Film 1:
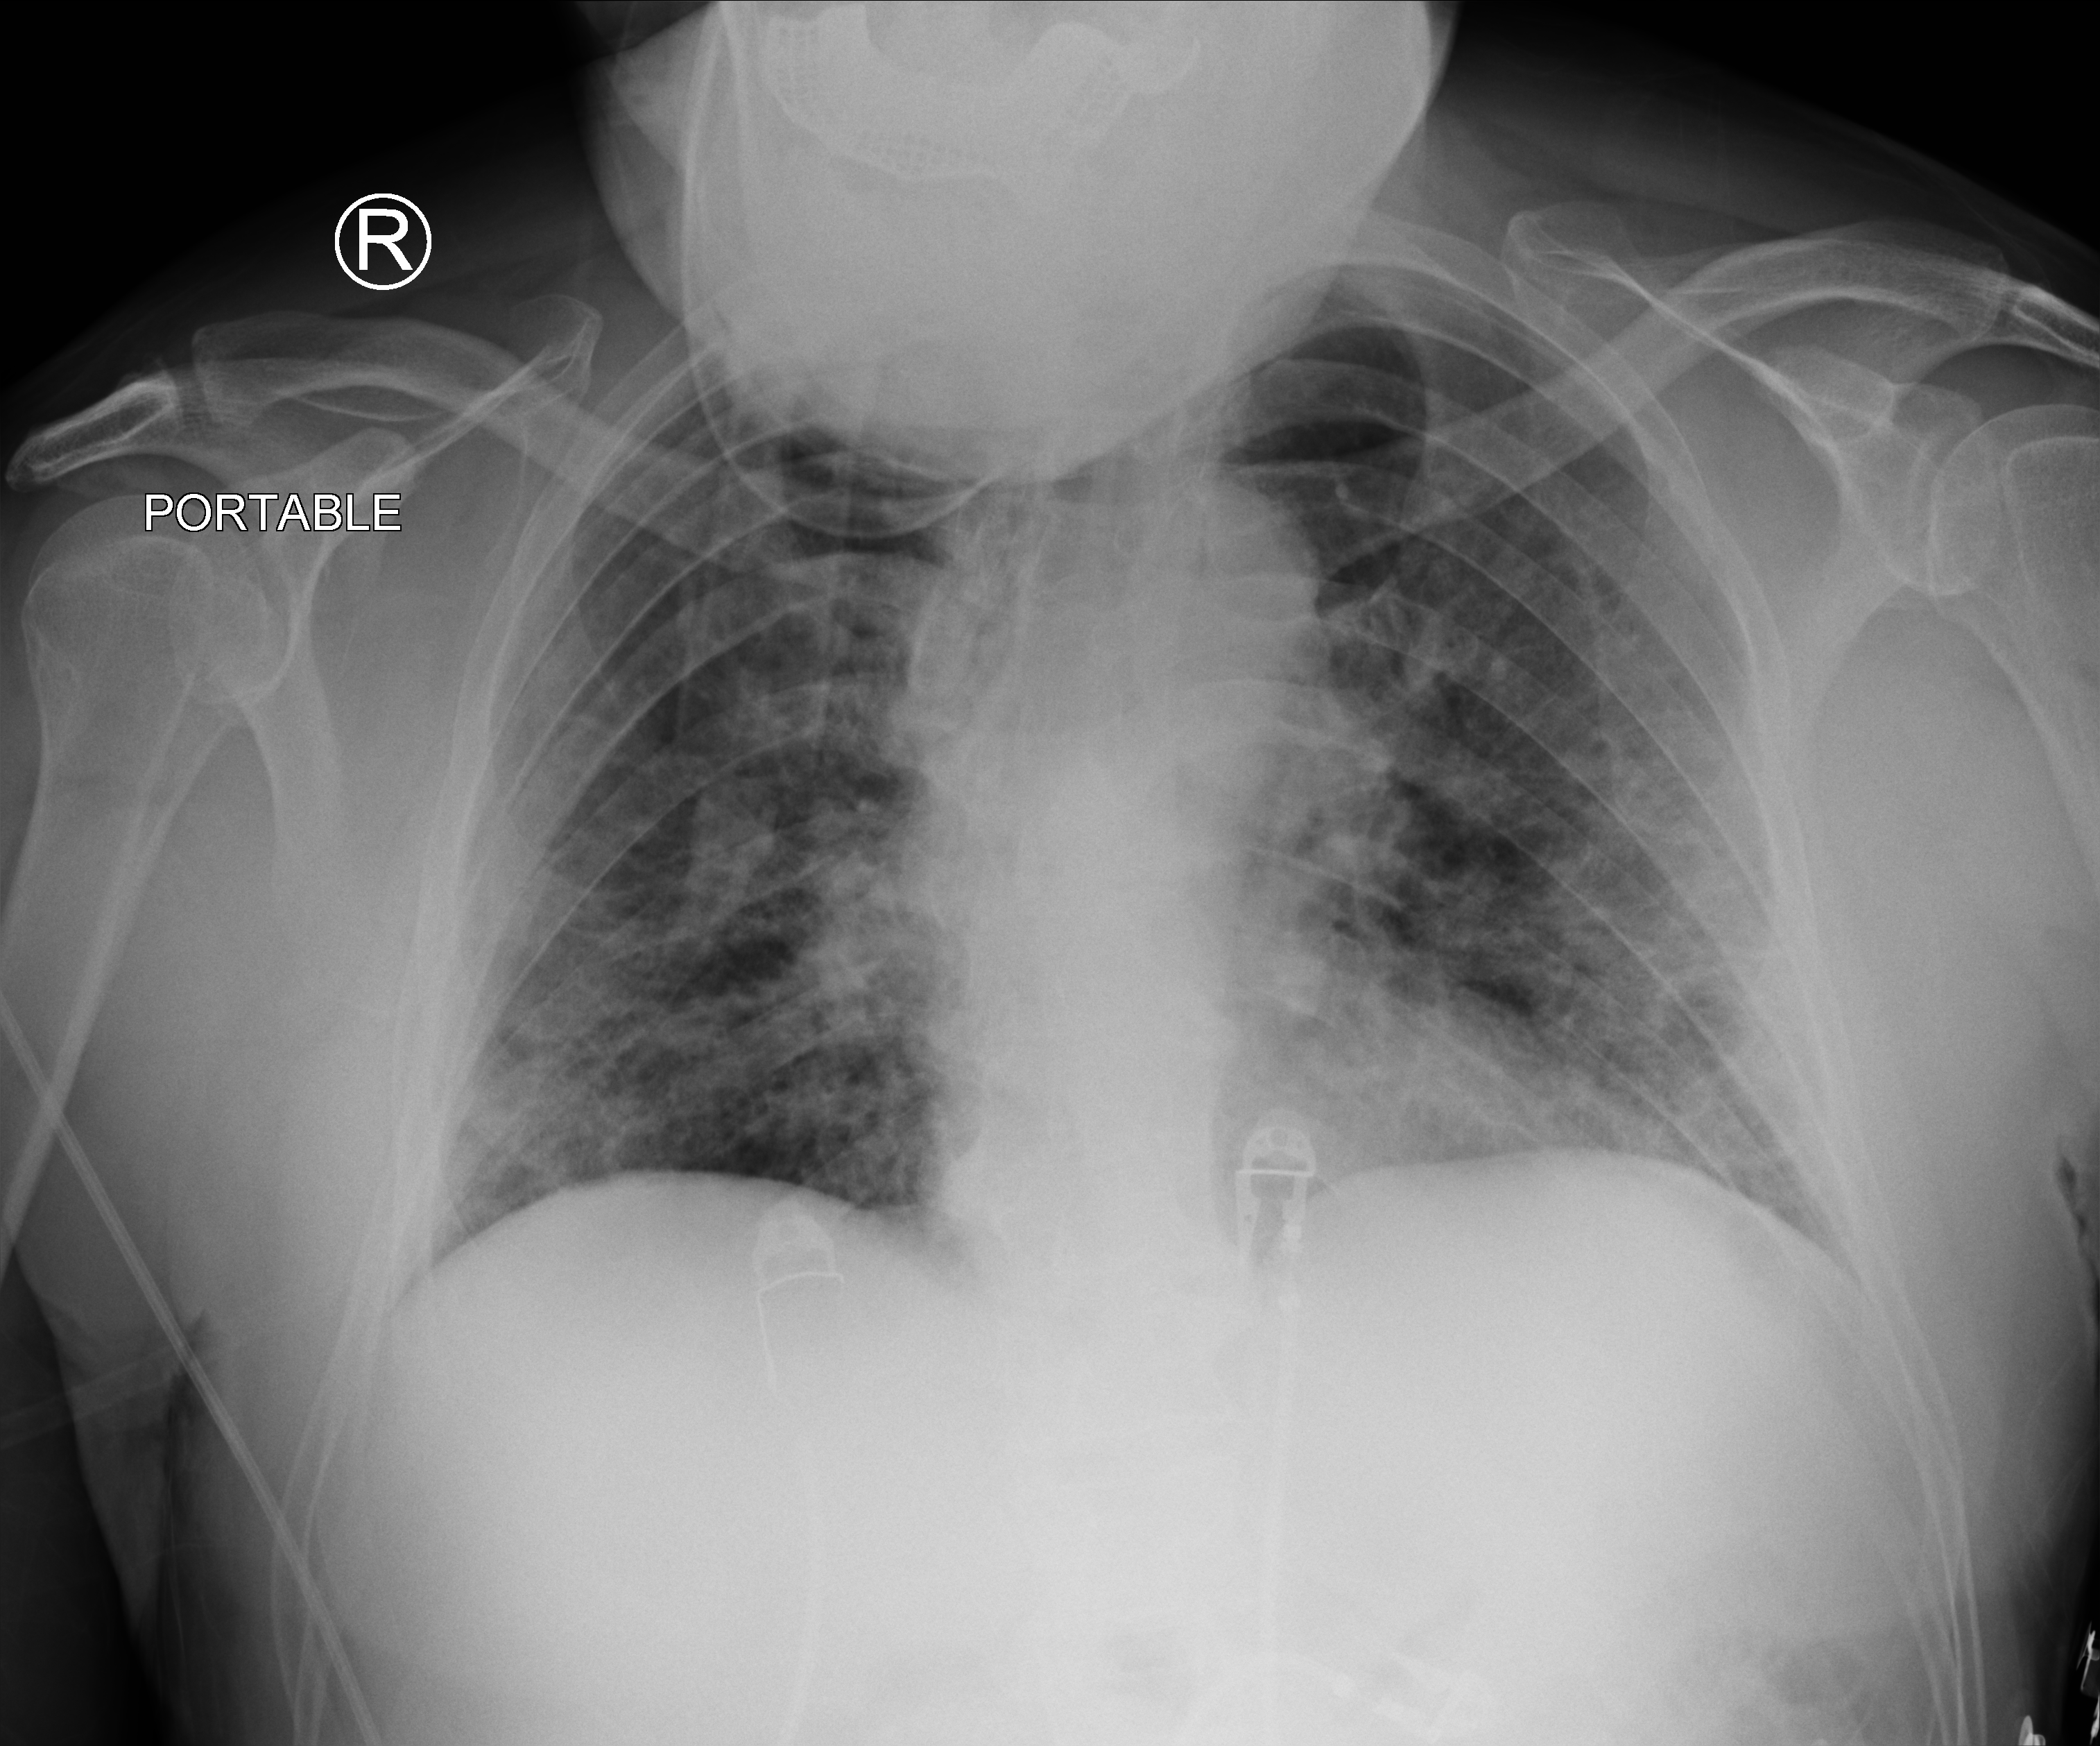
Frontal chest radiograph.
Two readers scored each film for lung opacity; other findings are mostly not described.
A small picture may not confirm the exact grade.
Right lung: mixed opacity, mostly ground-glass, involving 25–75% (readers differ). Left lung: mixed opacity, mostly ground-glass, involving 25–75% (readers differ).
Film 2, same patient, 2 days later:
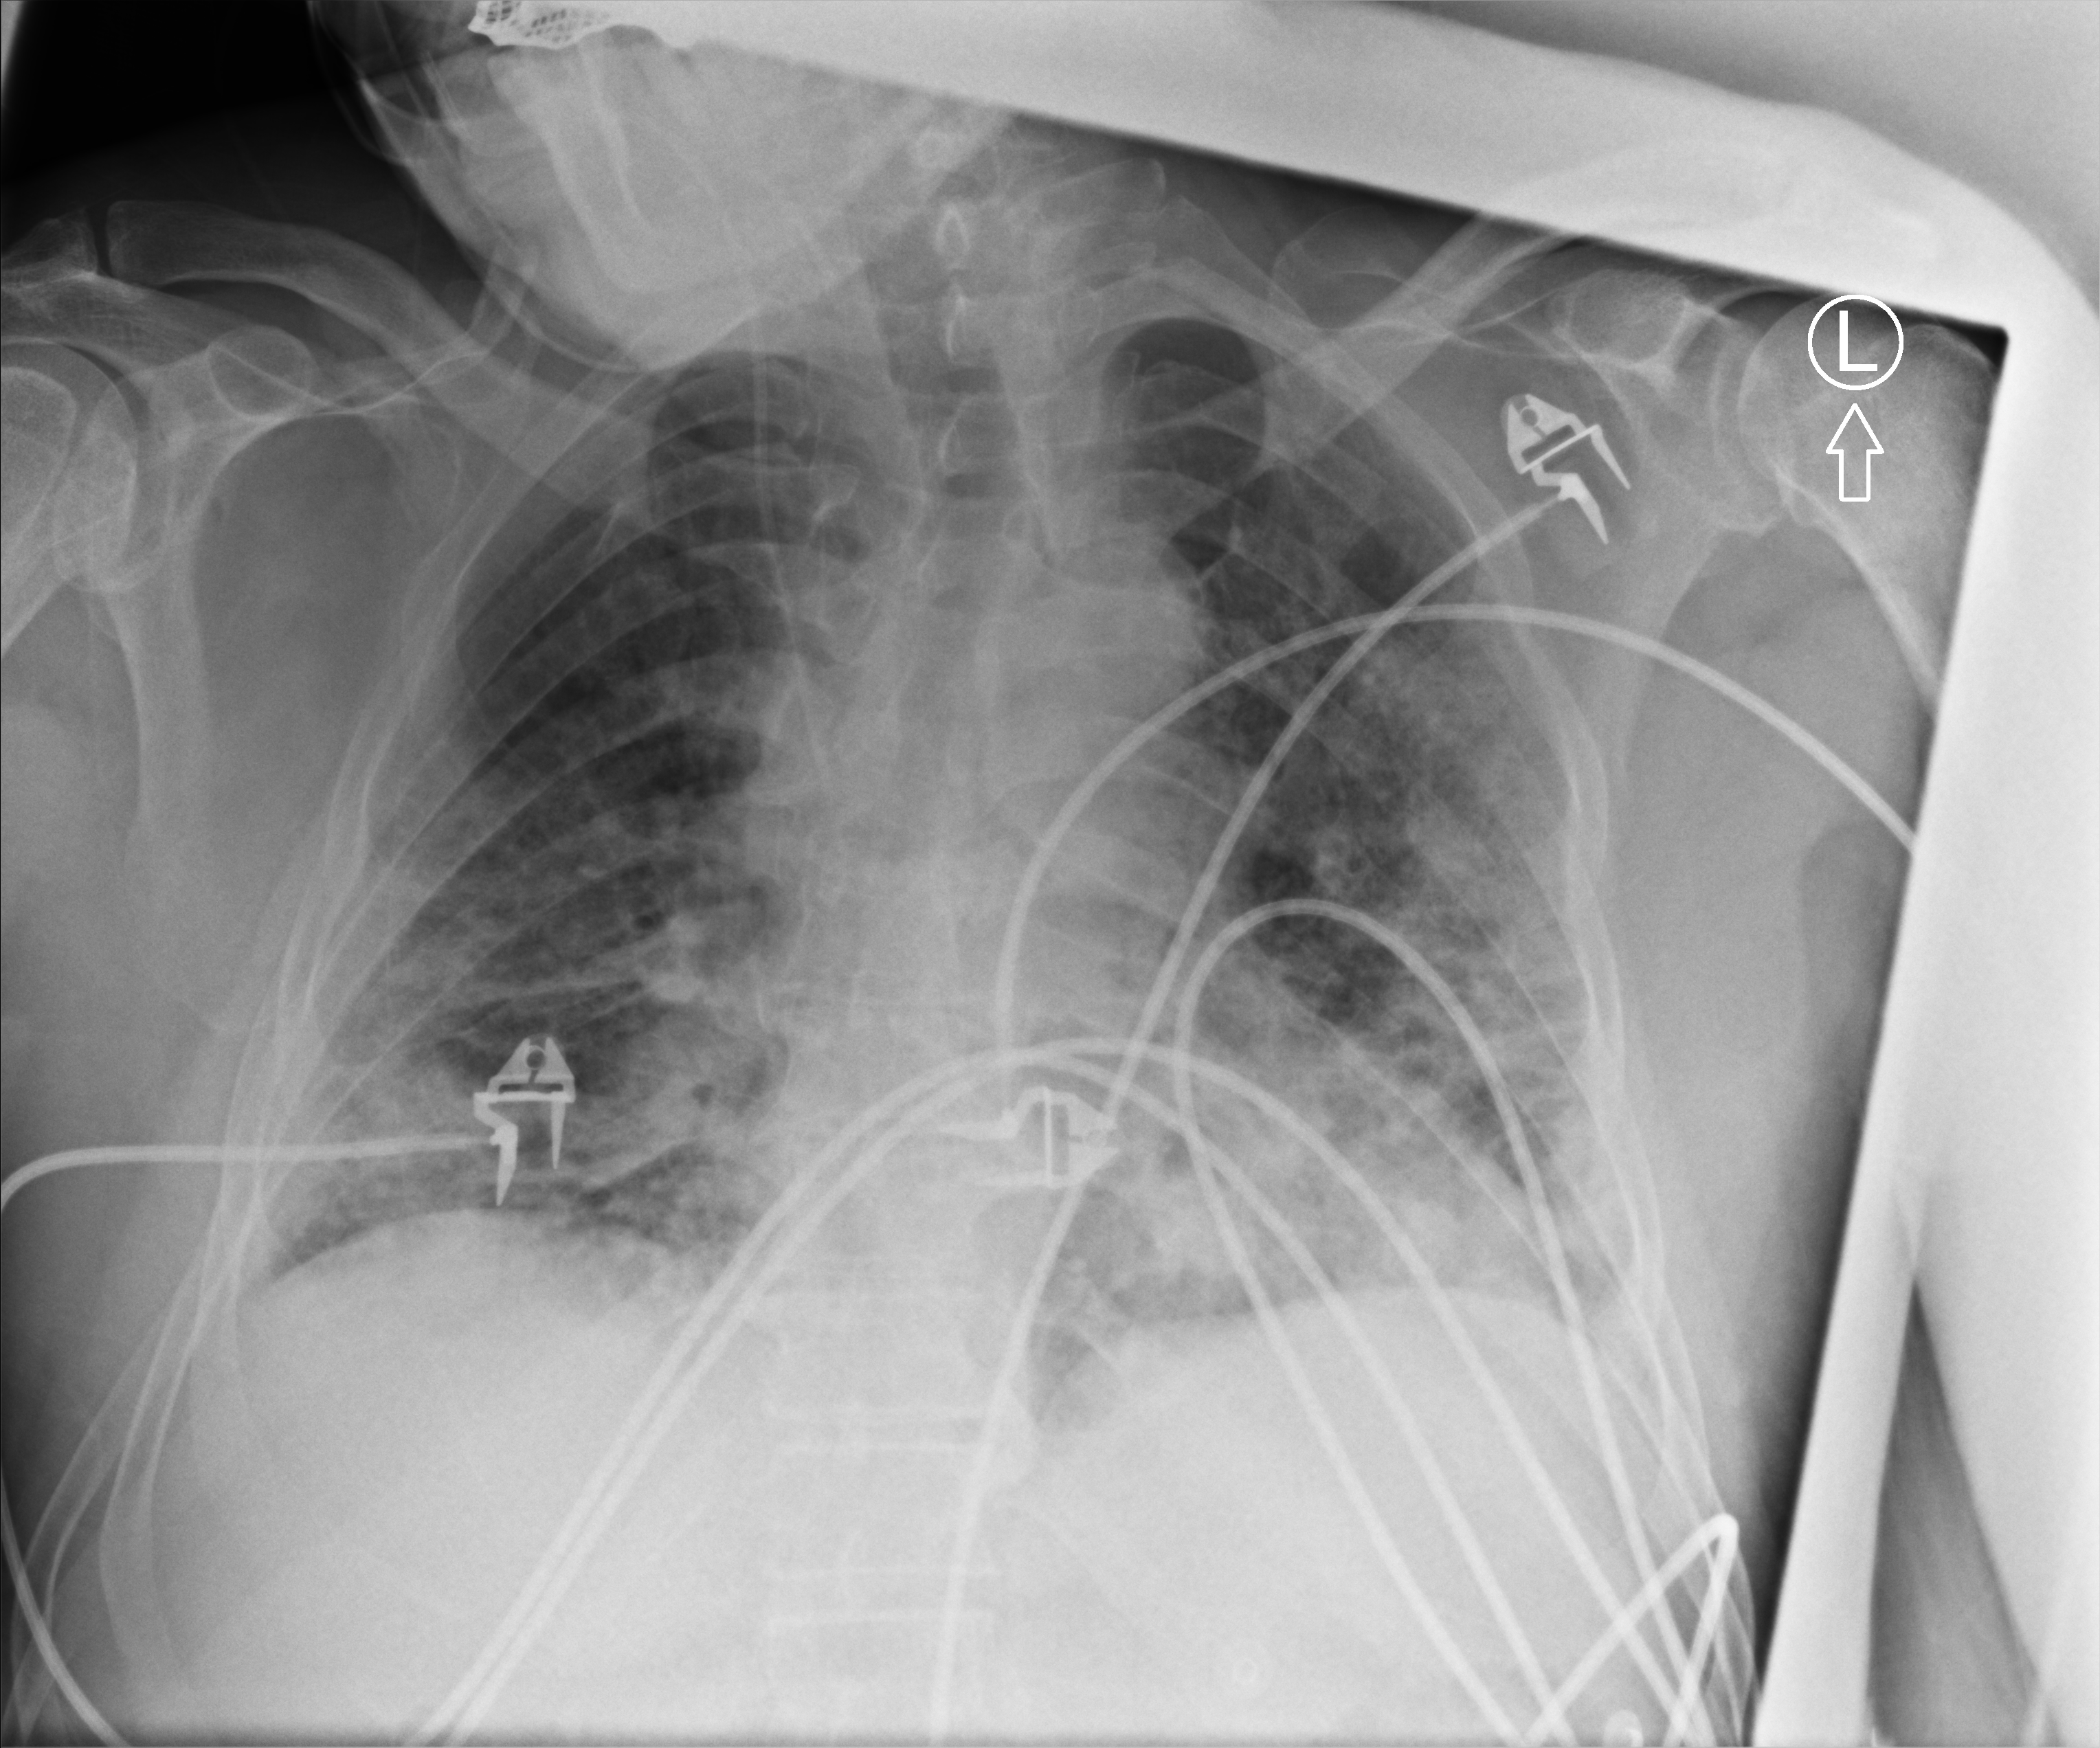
Right lung: one reader saw mixed opacity, mostly consolidation, involving 25–50%; the other saw mixed opacity, mostly ground-glass, involving 51–75%. Left lung: mixed opacity, mostly consolidation, involving 51–75%.
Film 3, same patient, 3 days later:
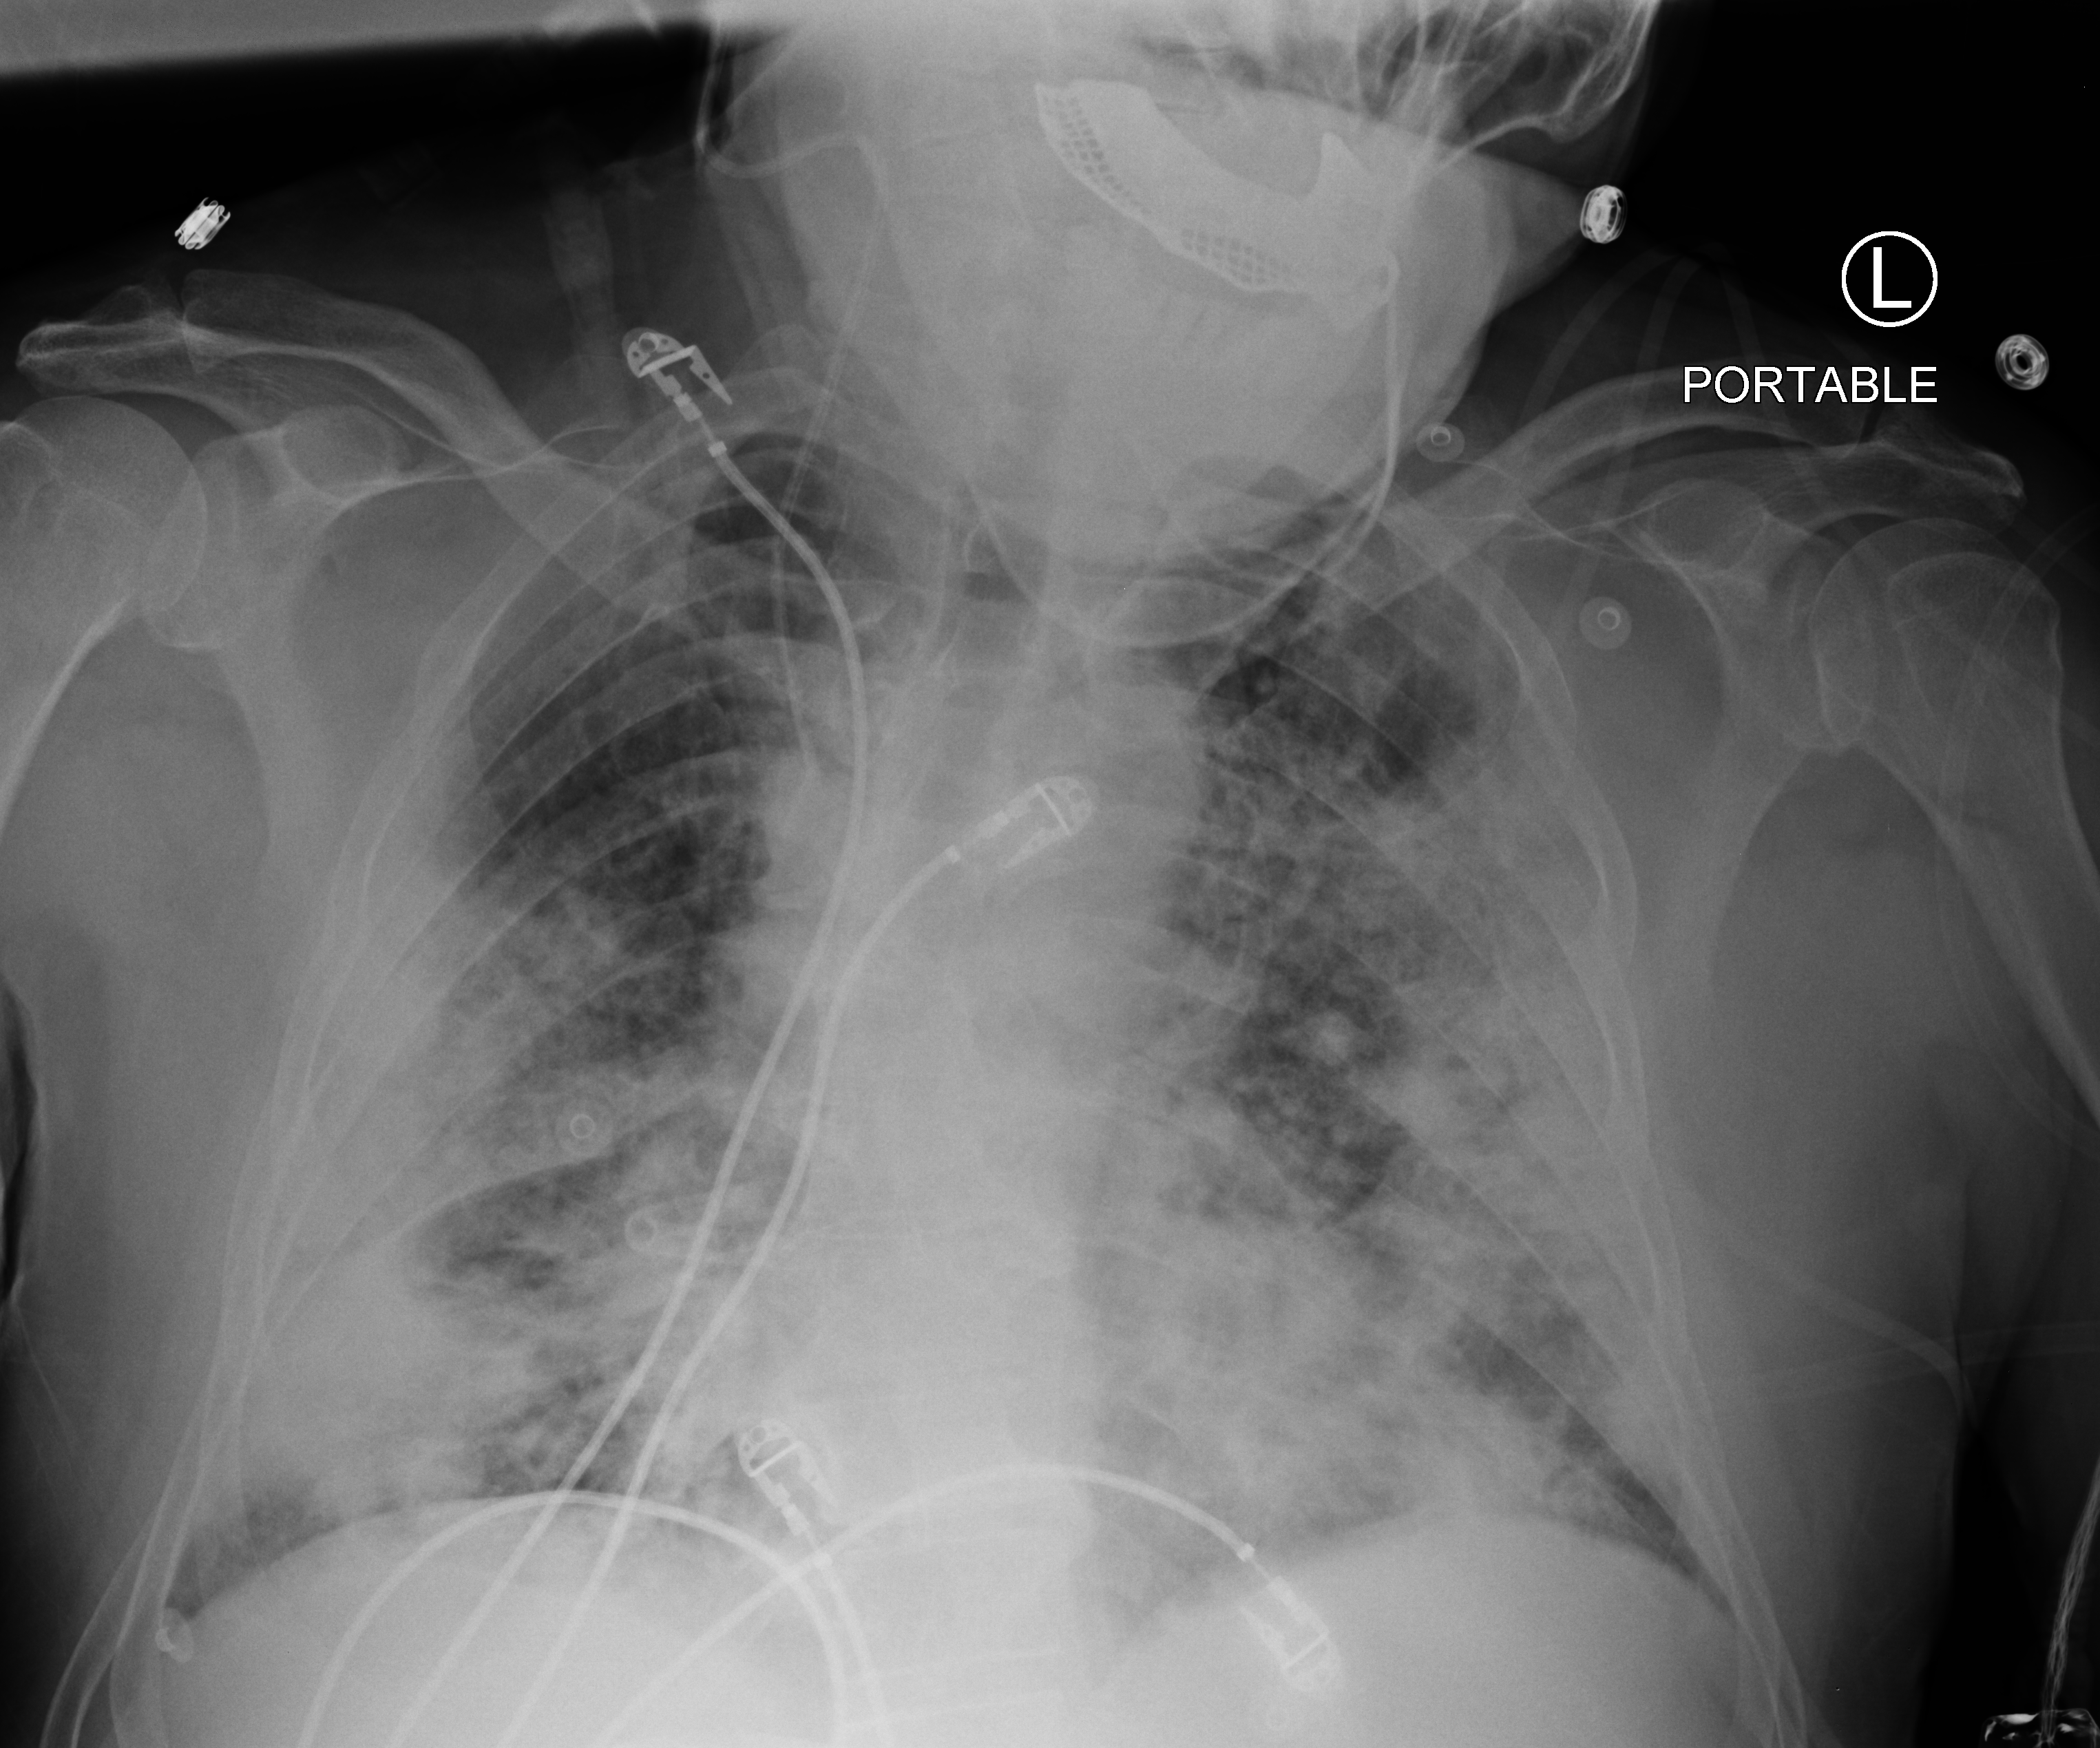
Right lung: mixed opacity, mostly consolidation, involving 51–75%. Left lung: mixed opacity, mostly consolidation, involving over 75%.
Mean total extent rose from 5 of 8 on the first film to 7 on the last.